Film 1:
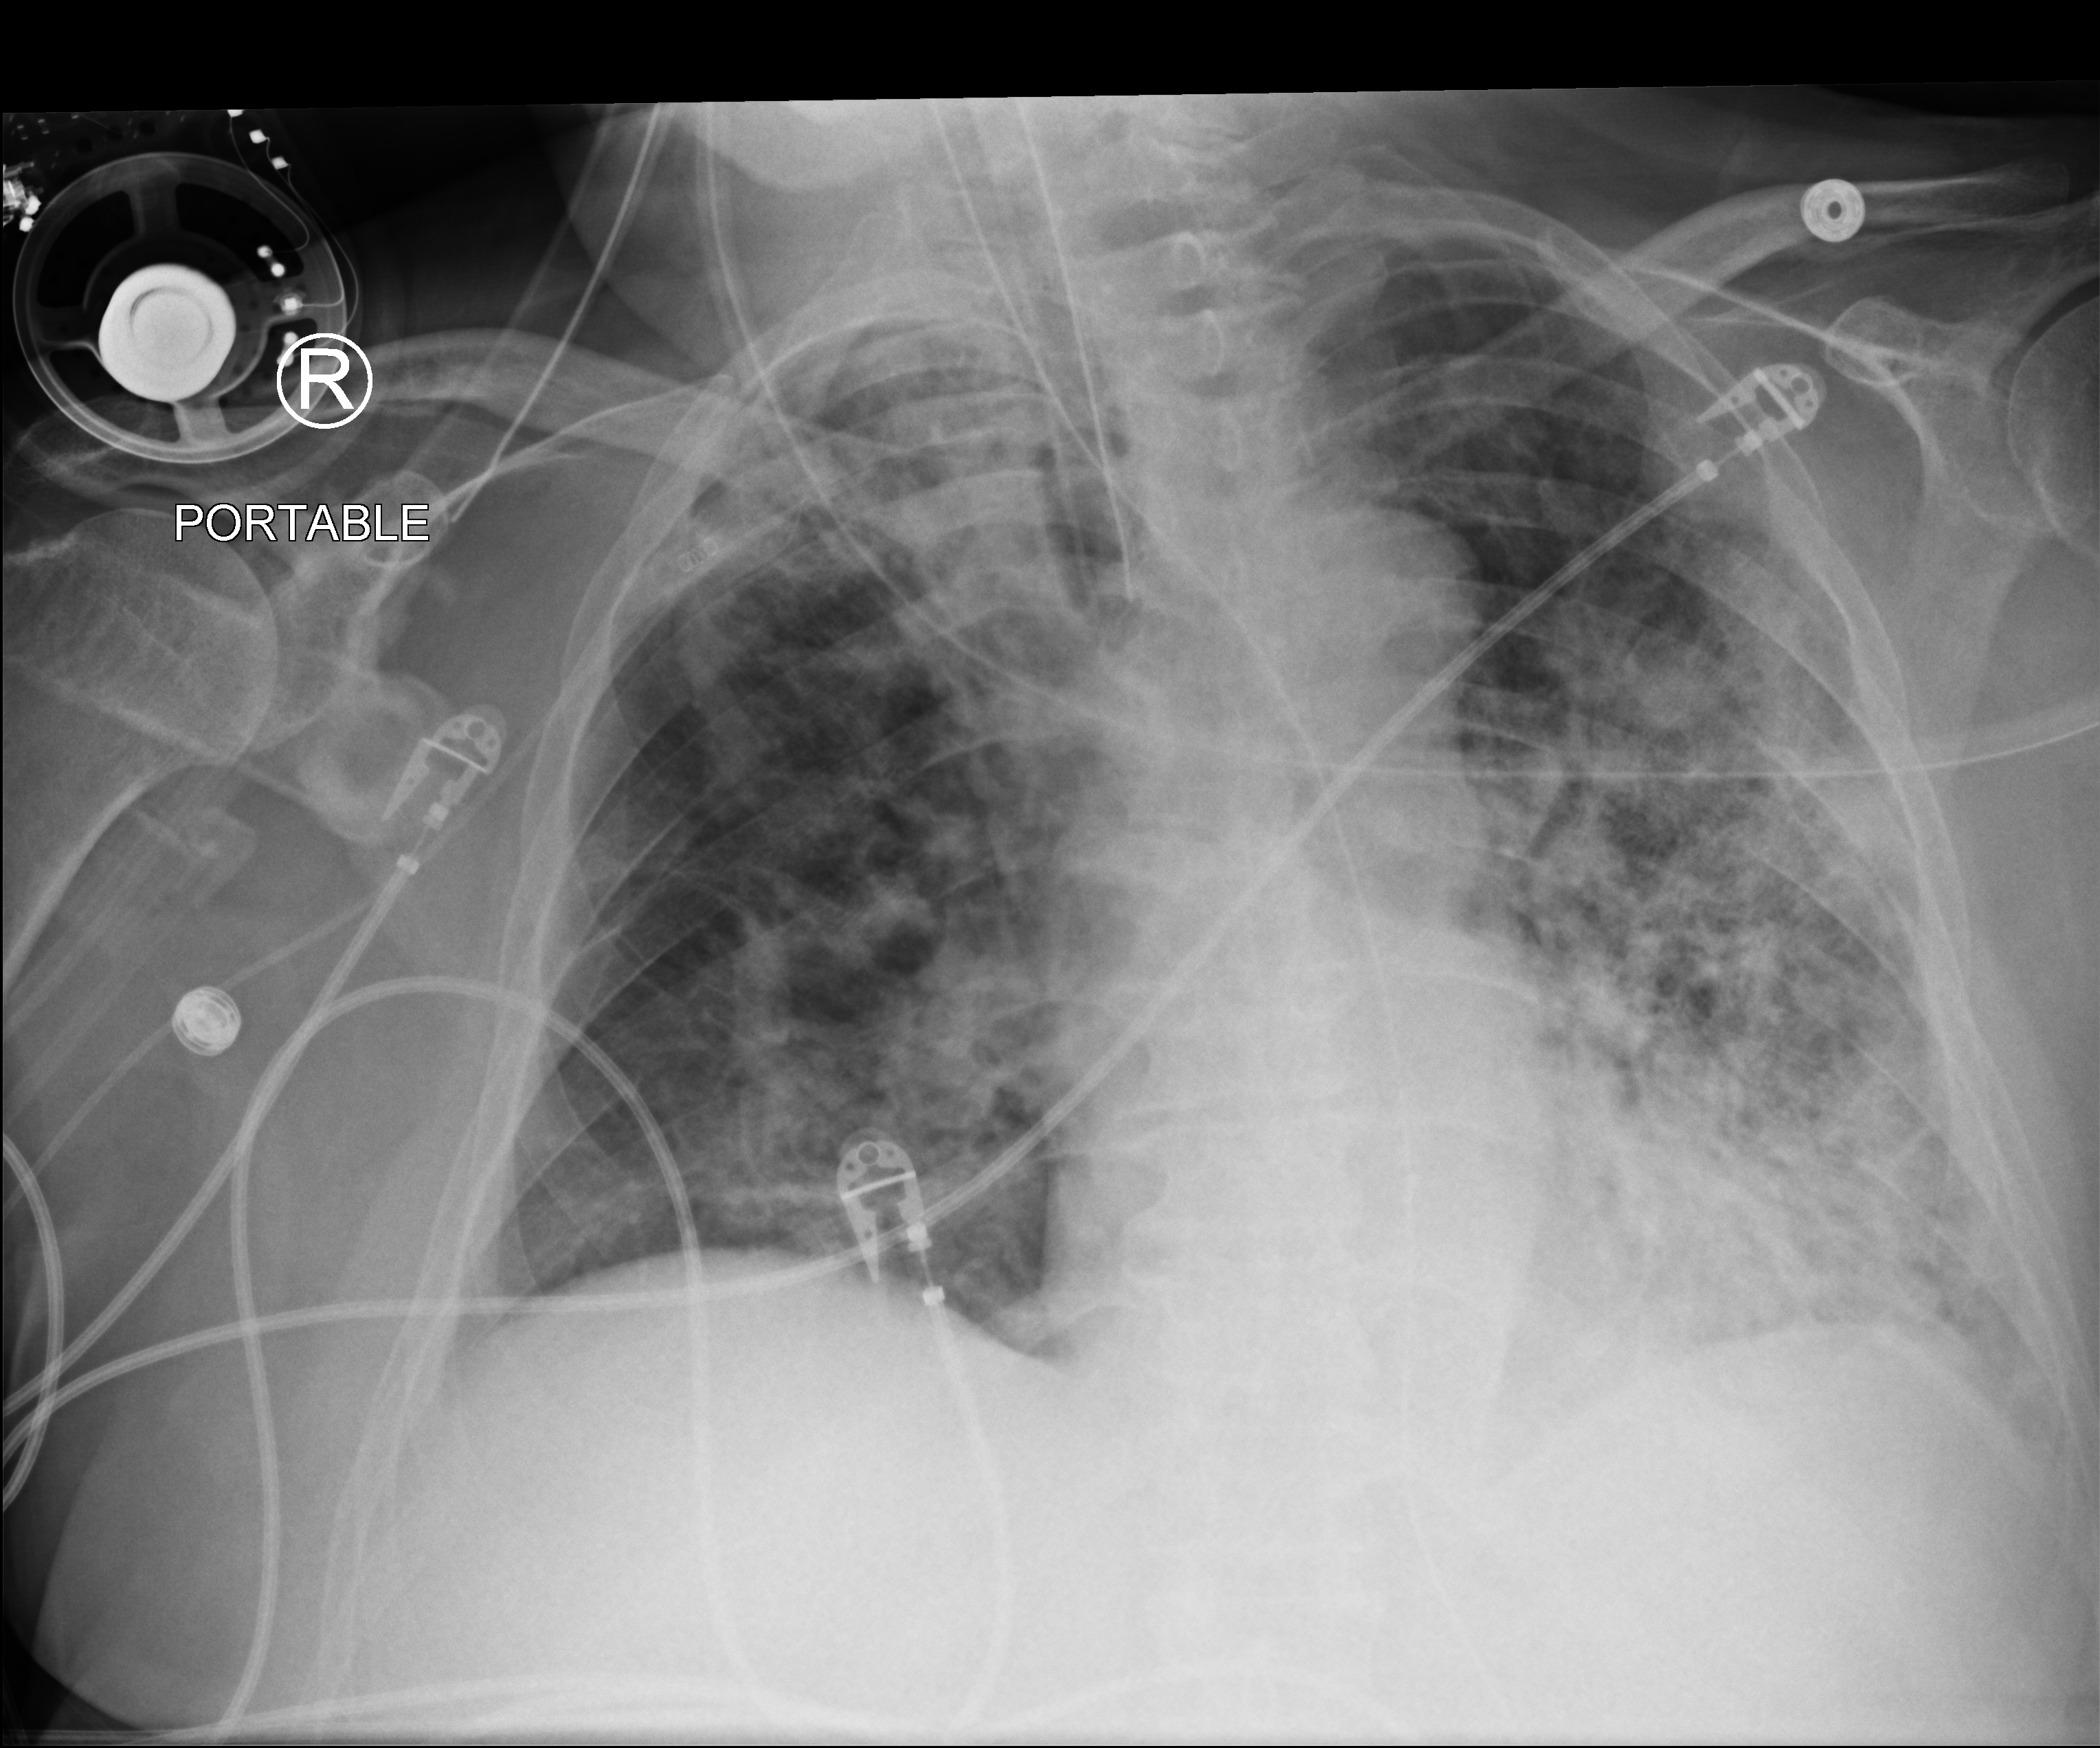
Chest X-ray, frontal view.
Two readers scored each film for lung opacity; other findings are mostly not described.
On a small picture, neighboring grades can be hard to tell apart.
Right lung: mixed opacity, mostly consolidation, involving over 75%. Left lung: mixed opacity, mostly consolidation, involving over 75%.
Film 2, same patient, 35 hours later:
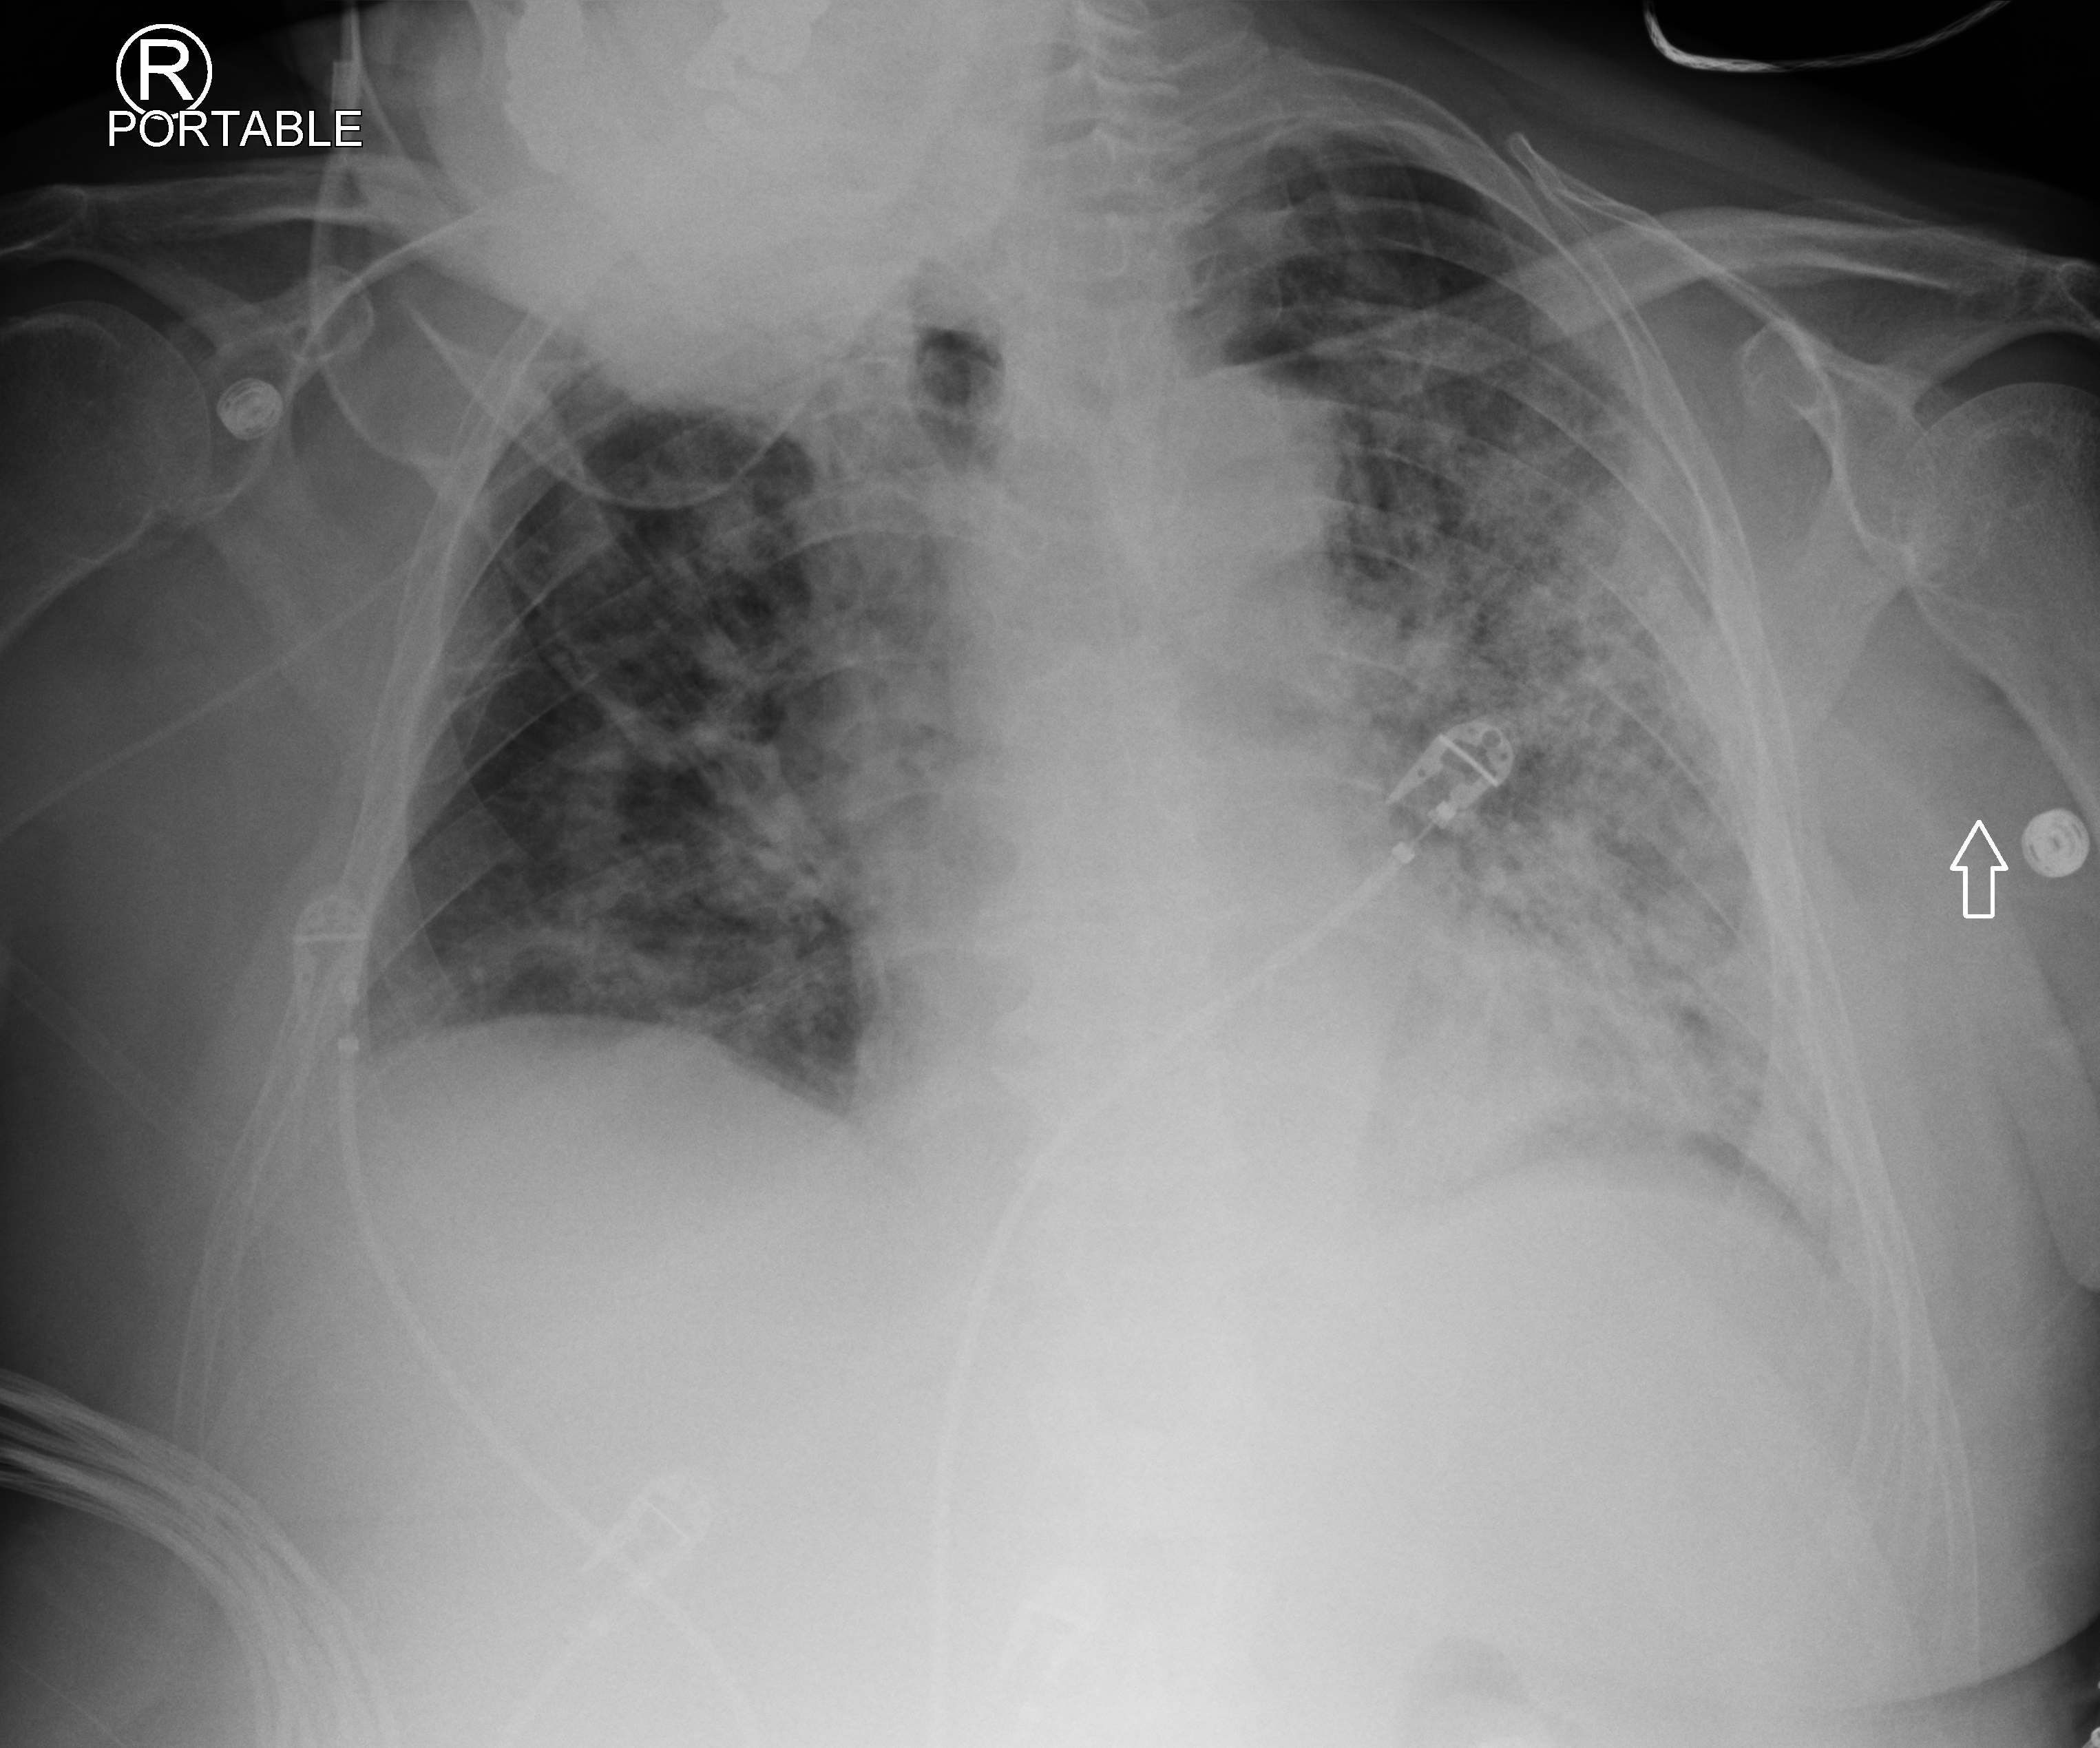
Right lung: mixed opacity, mostly ground-glass, involving 51–100% (readers differ). Left lung: mixed opacity, mostly consolidation, involving over 75%.
From the first film to the last, mean total extent fell from 8 to 7.5 of 8.